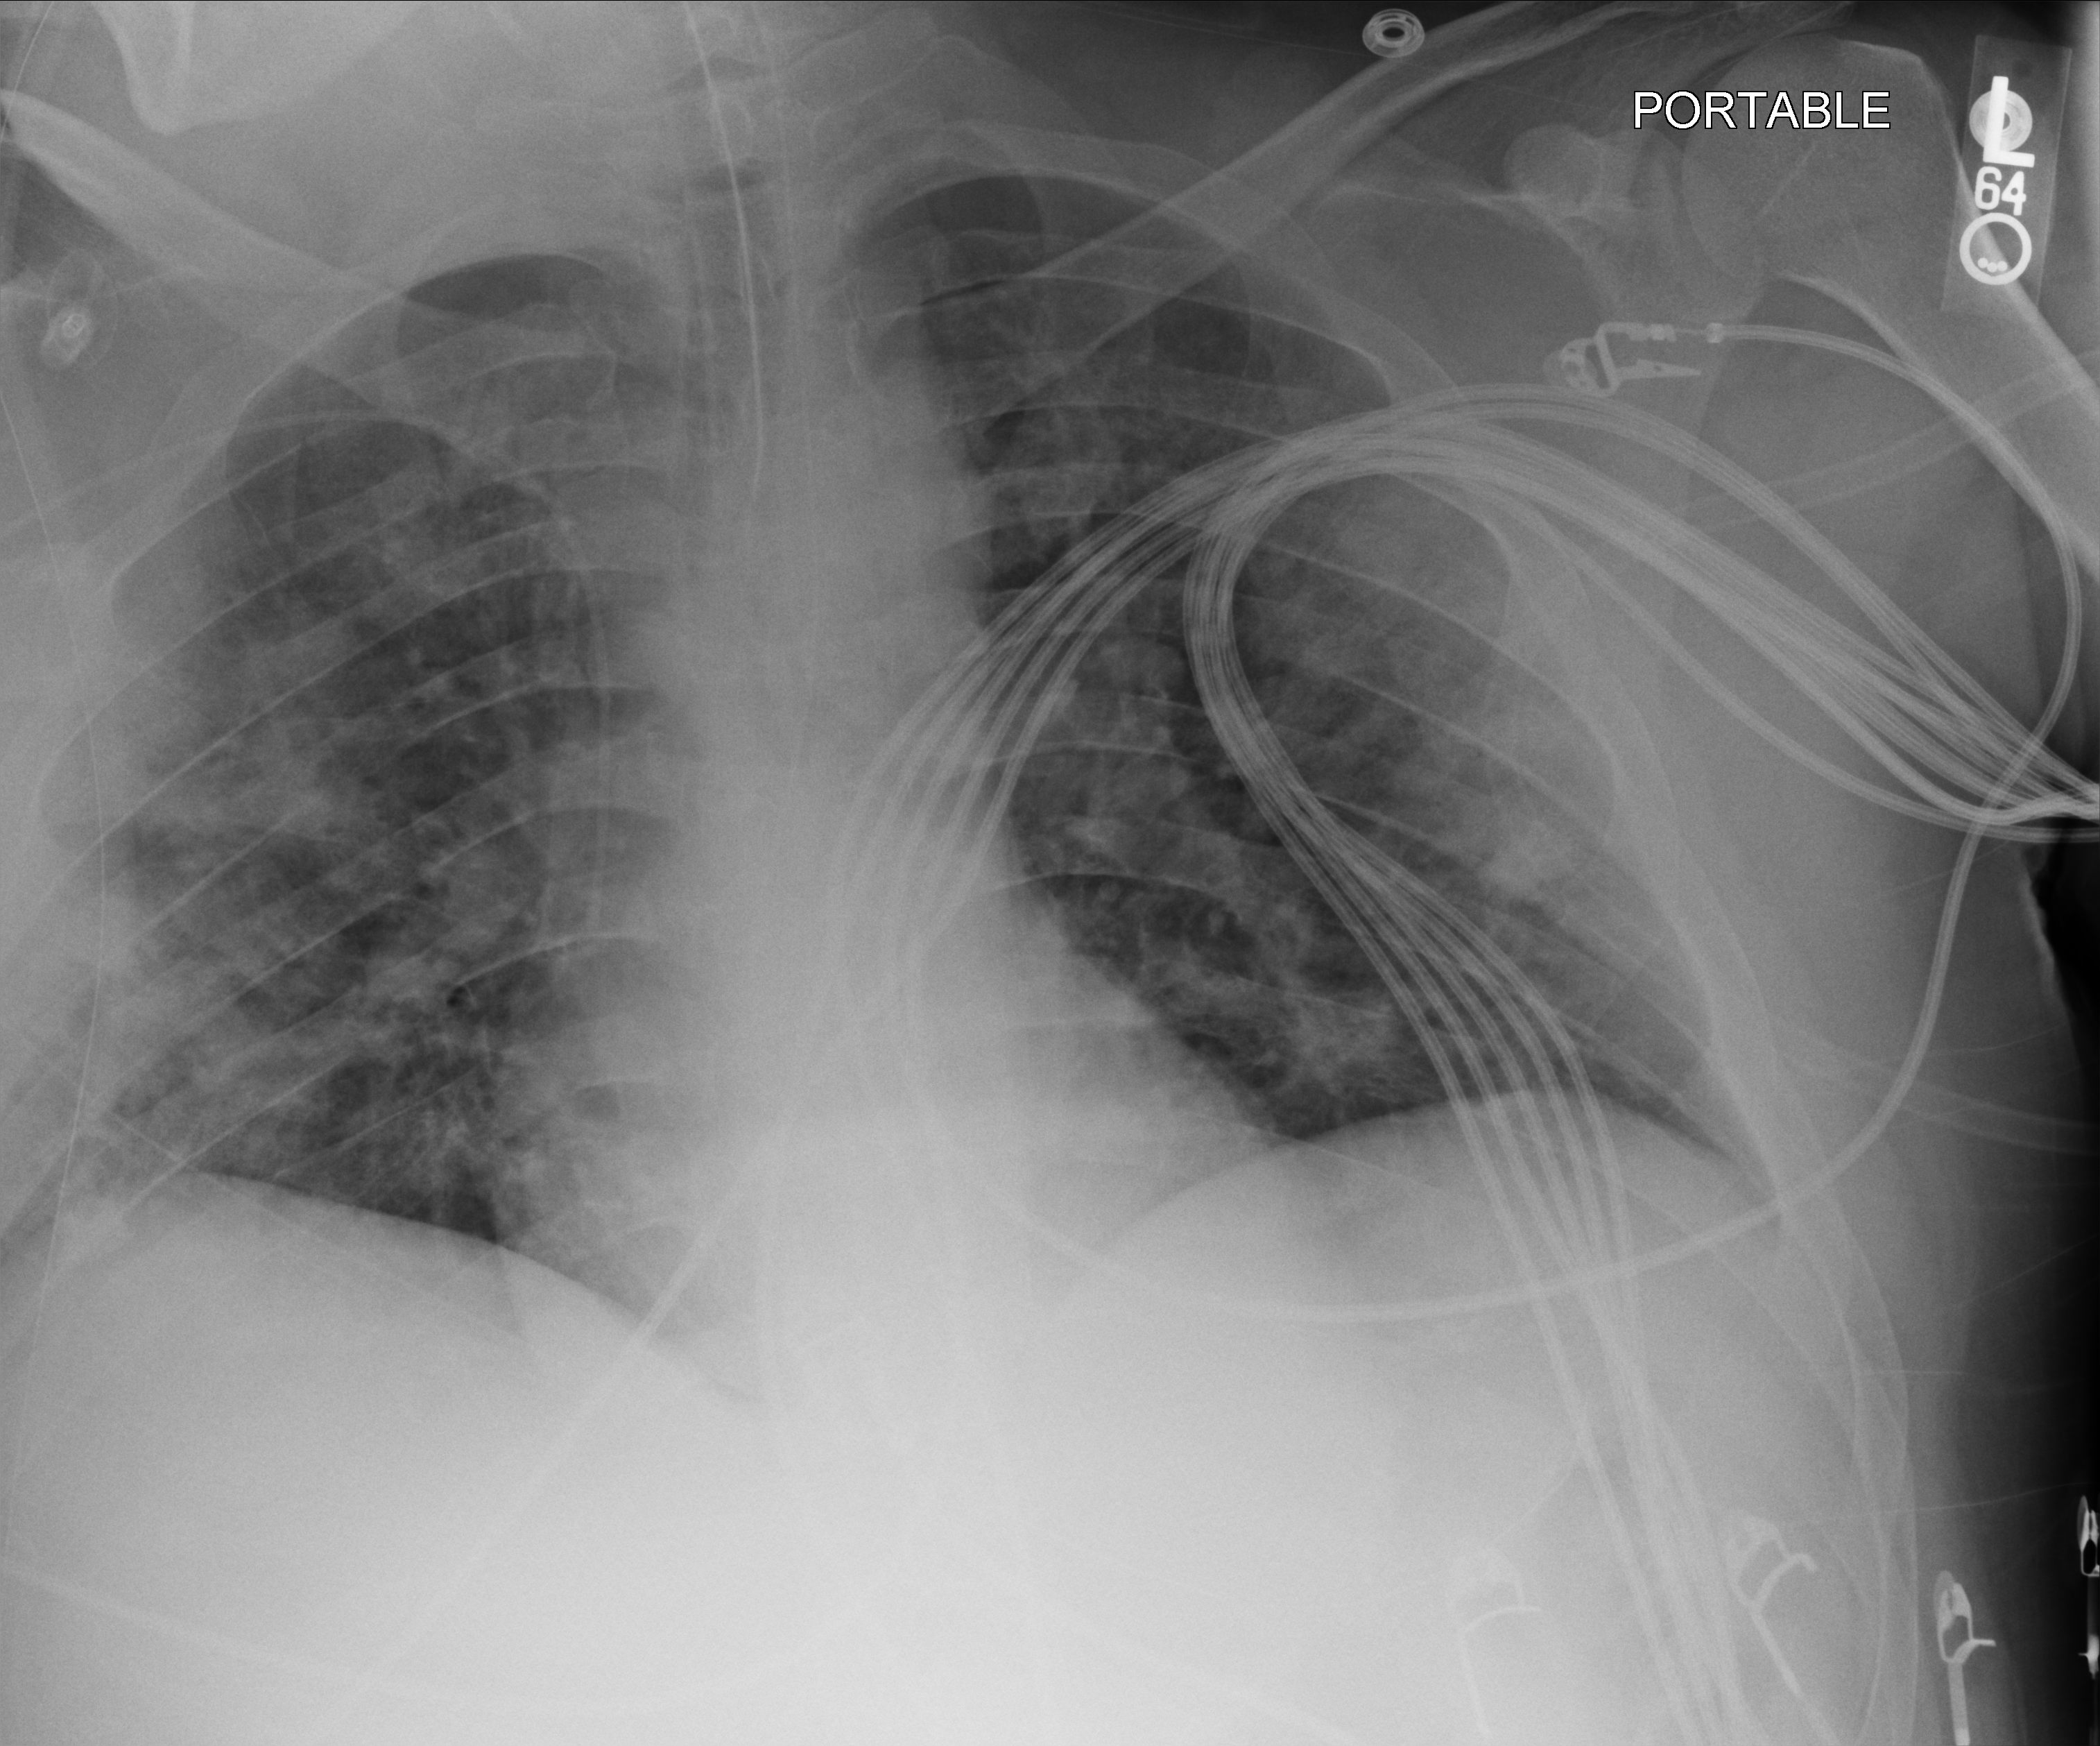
Chest X-ray, frontal view.
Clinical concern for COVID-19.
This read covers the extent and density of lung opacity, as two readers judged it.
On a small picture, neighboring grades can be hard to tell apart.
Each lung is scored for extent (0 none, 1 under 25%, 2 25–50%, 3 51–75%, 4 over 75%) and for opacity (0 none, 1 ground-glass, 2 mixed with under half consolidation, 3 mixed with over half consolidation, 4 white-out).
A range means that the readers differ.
Right lung extent 3–4, opacity 1–2; left lung extent 2–3, opacity 1. Mean totals: extent 6 of 8, opacity 2.5 of 8.